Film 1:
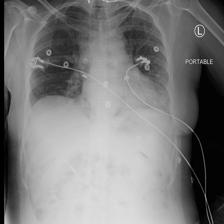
Frontal chest film.
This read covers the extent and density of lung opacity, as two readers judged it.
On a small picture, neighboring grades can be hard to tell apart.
Right lung: clear. Left lung: one reader saw mixed opacity, mostly ground-glass, involving 25–50%; the other saw ground-glass opacity, involving under 25%.
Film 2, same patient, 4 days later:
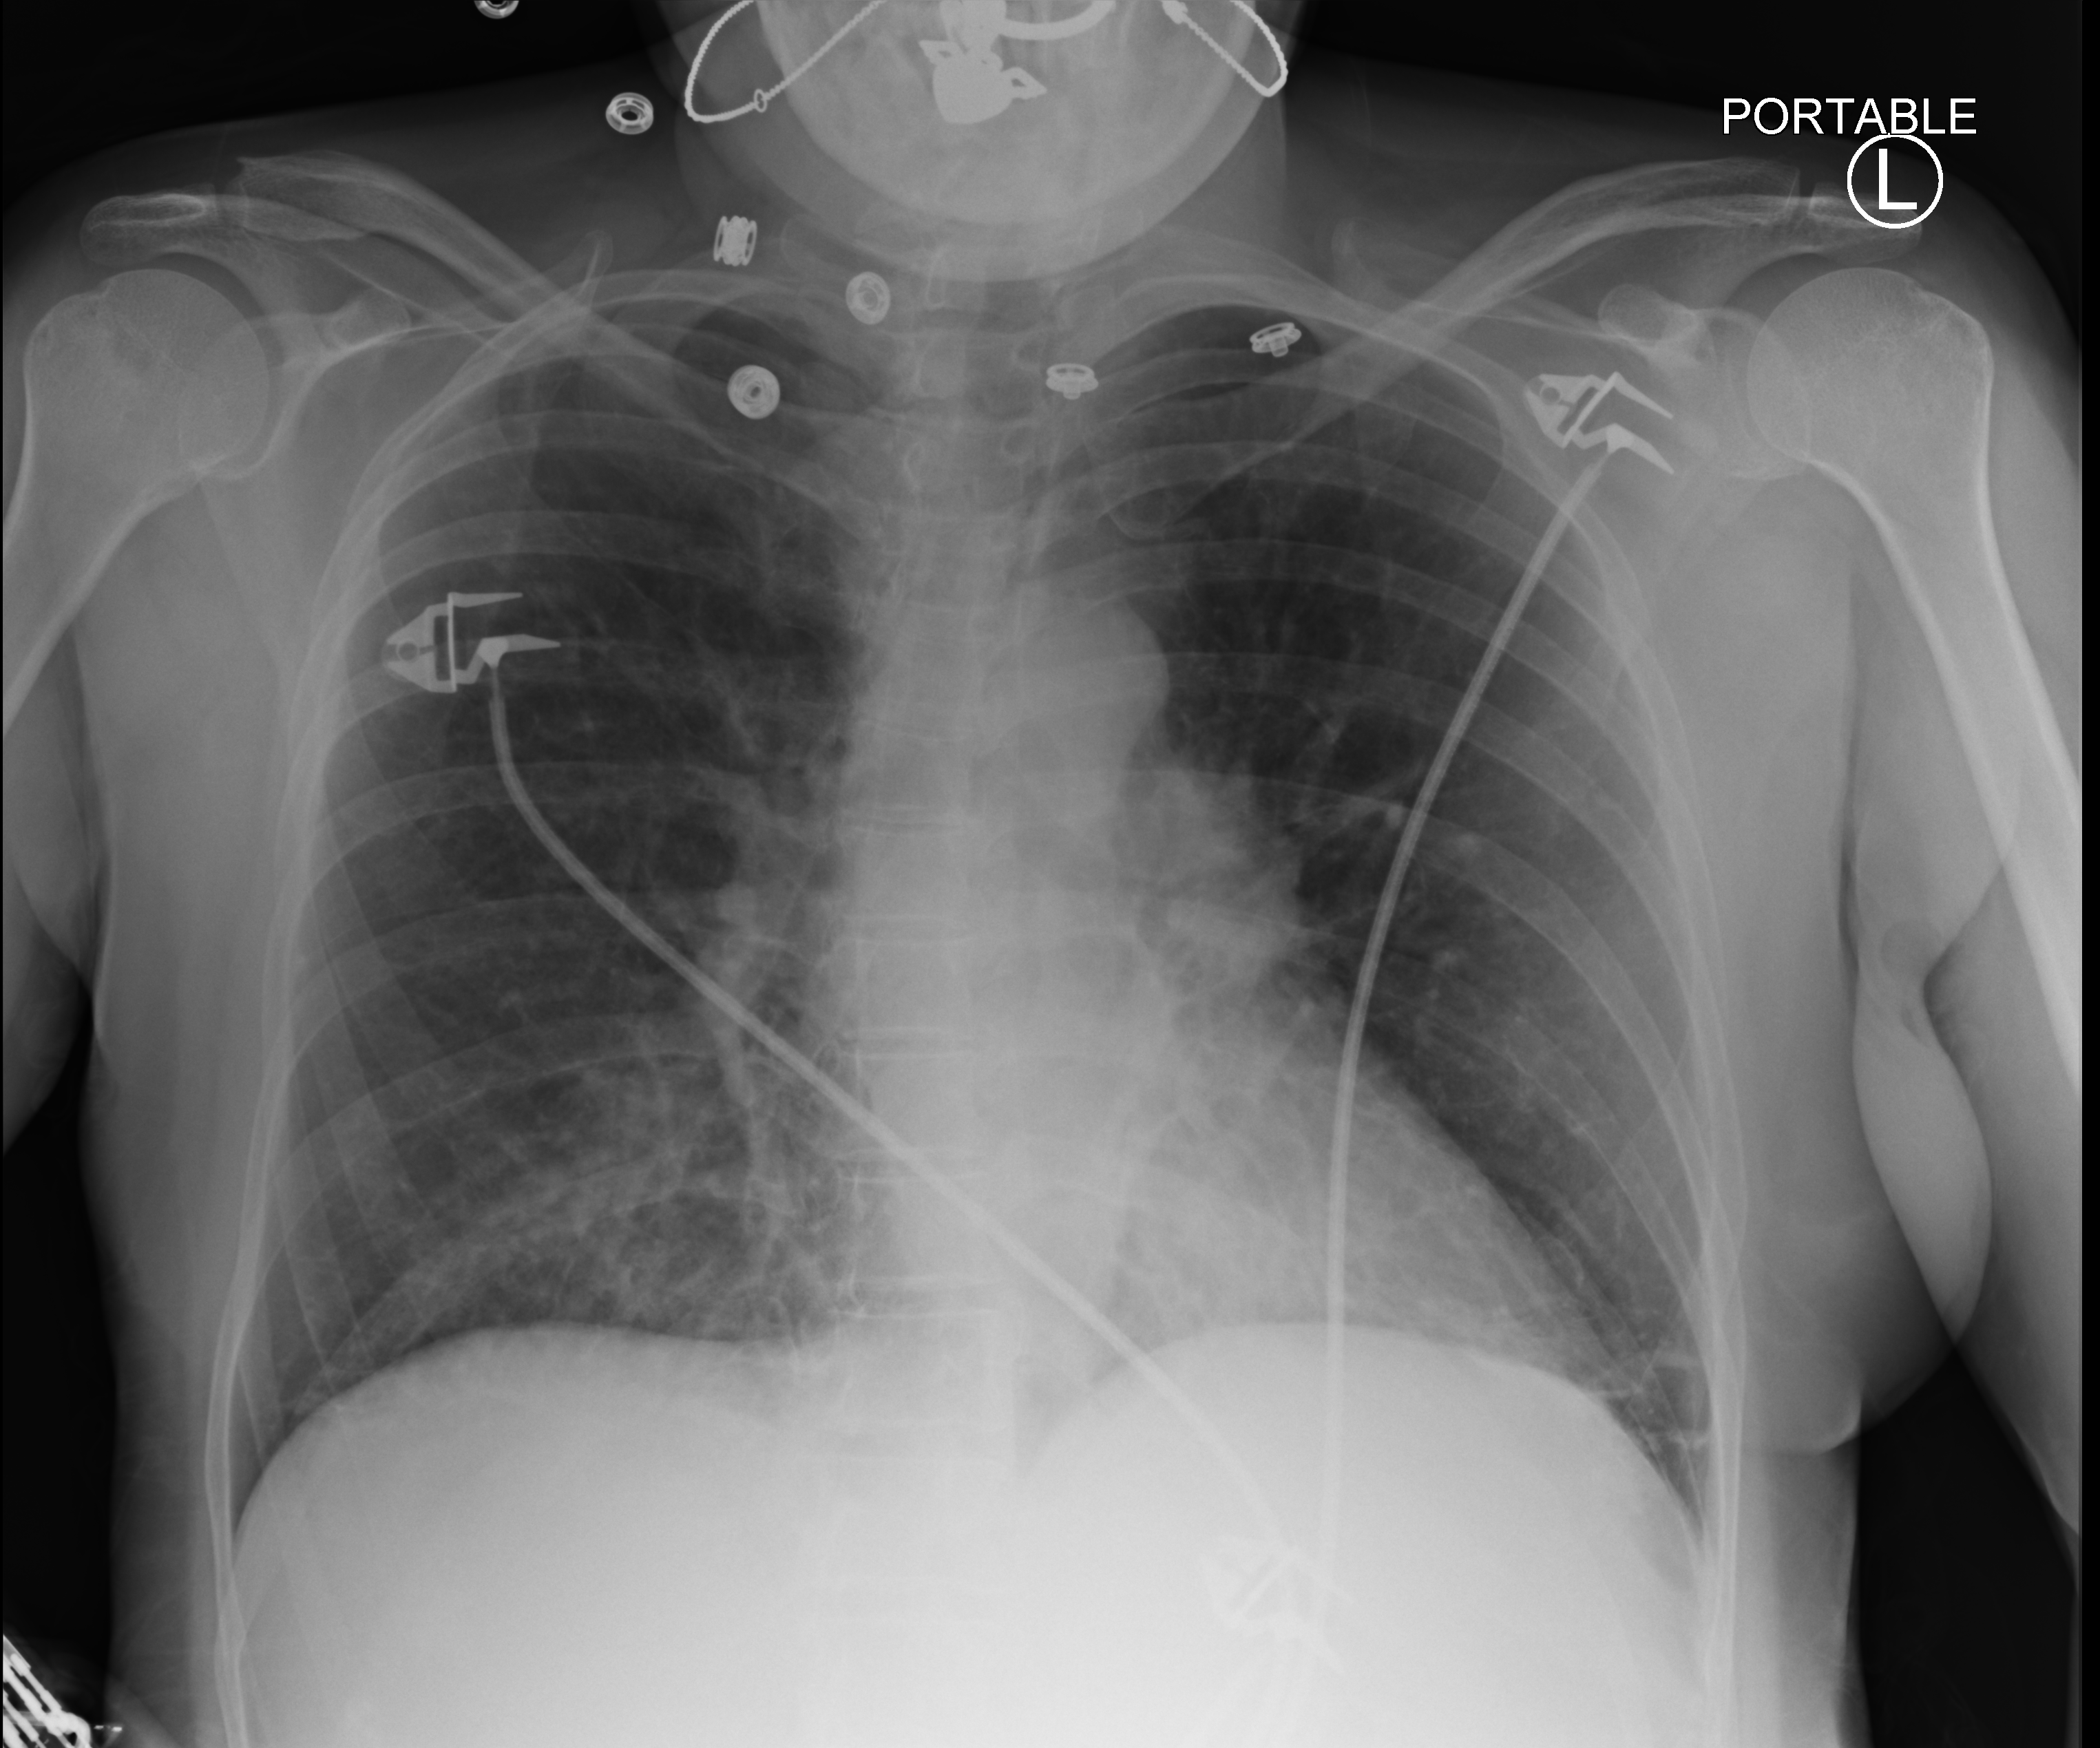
Right lung: ground-glass opacity, involving under 25%. Left lung: clear to one reader; ground-glass opacity involving under 25% to the other.
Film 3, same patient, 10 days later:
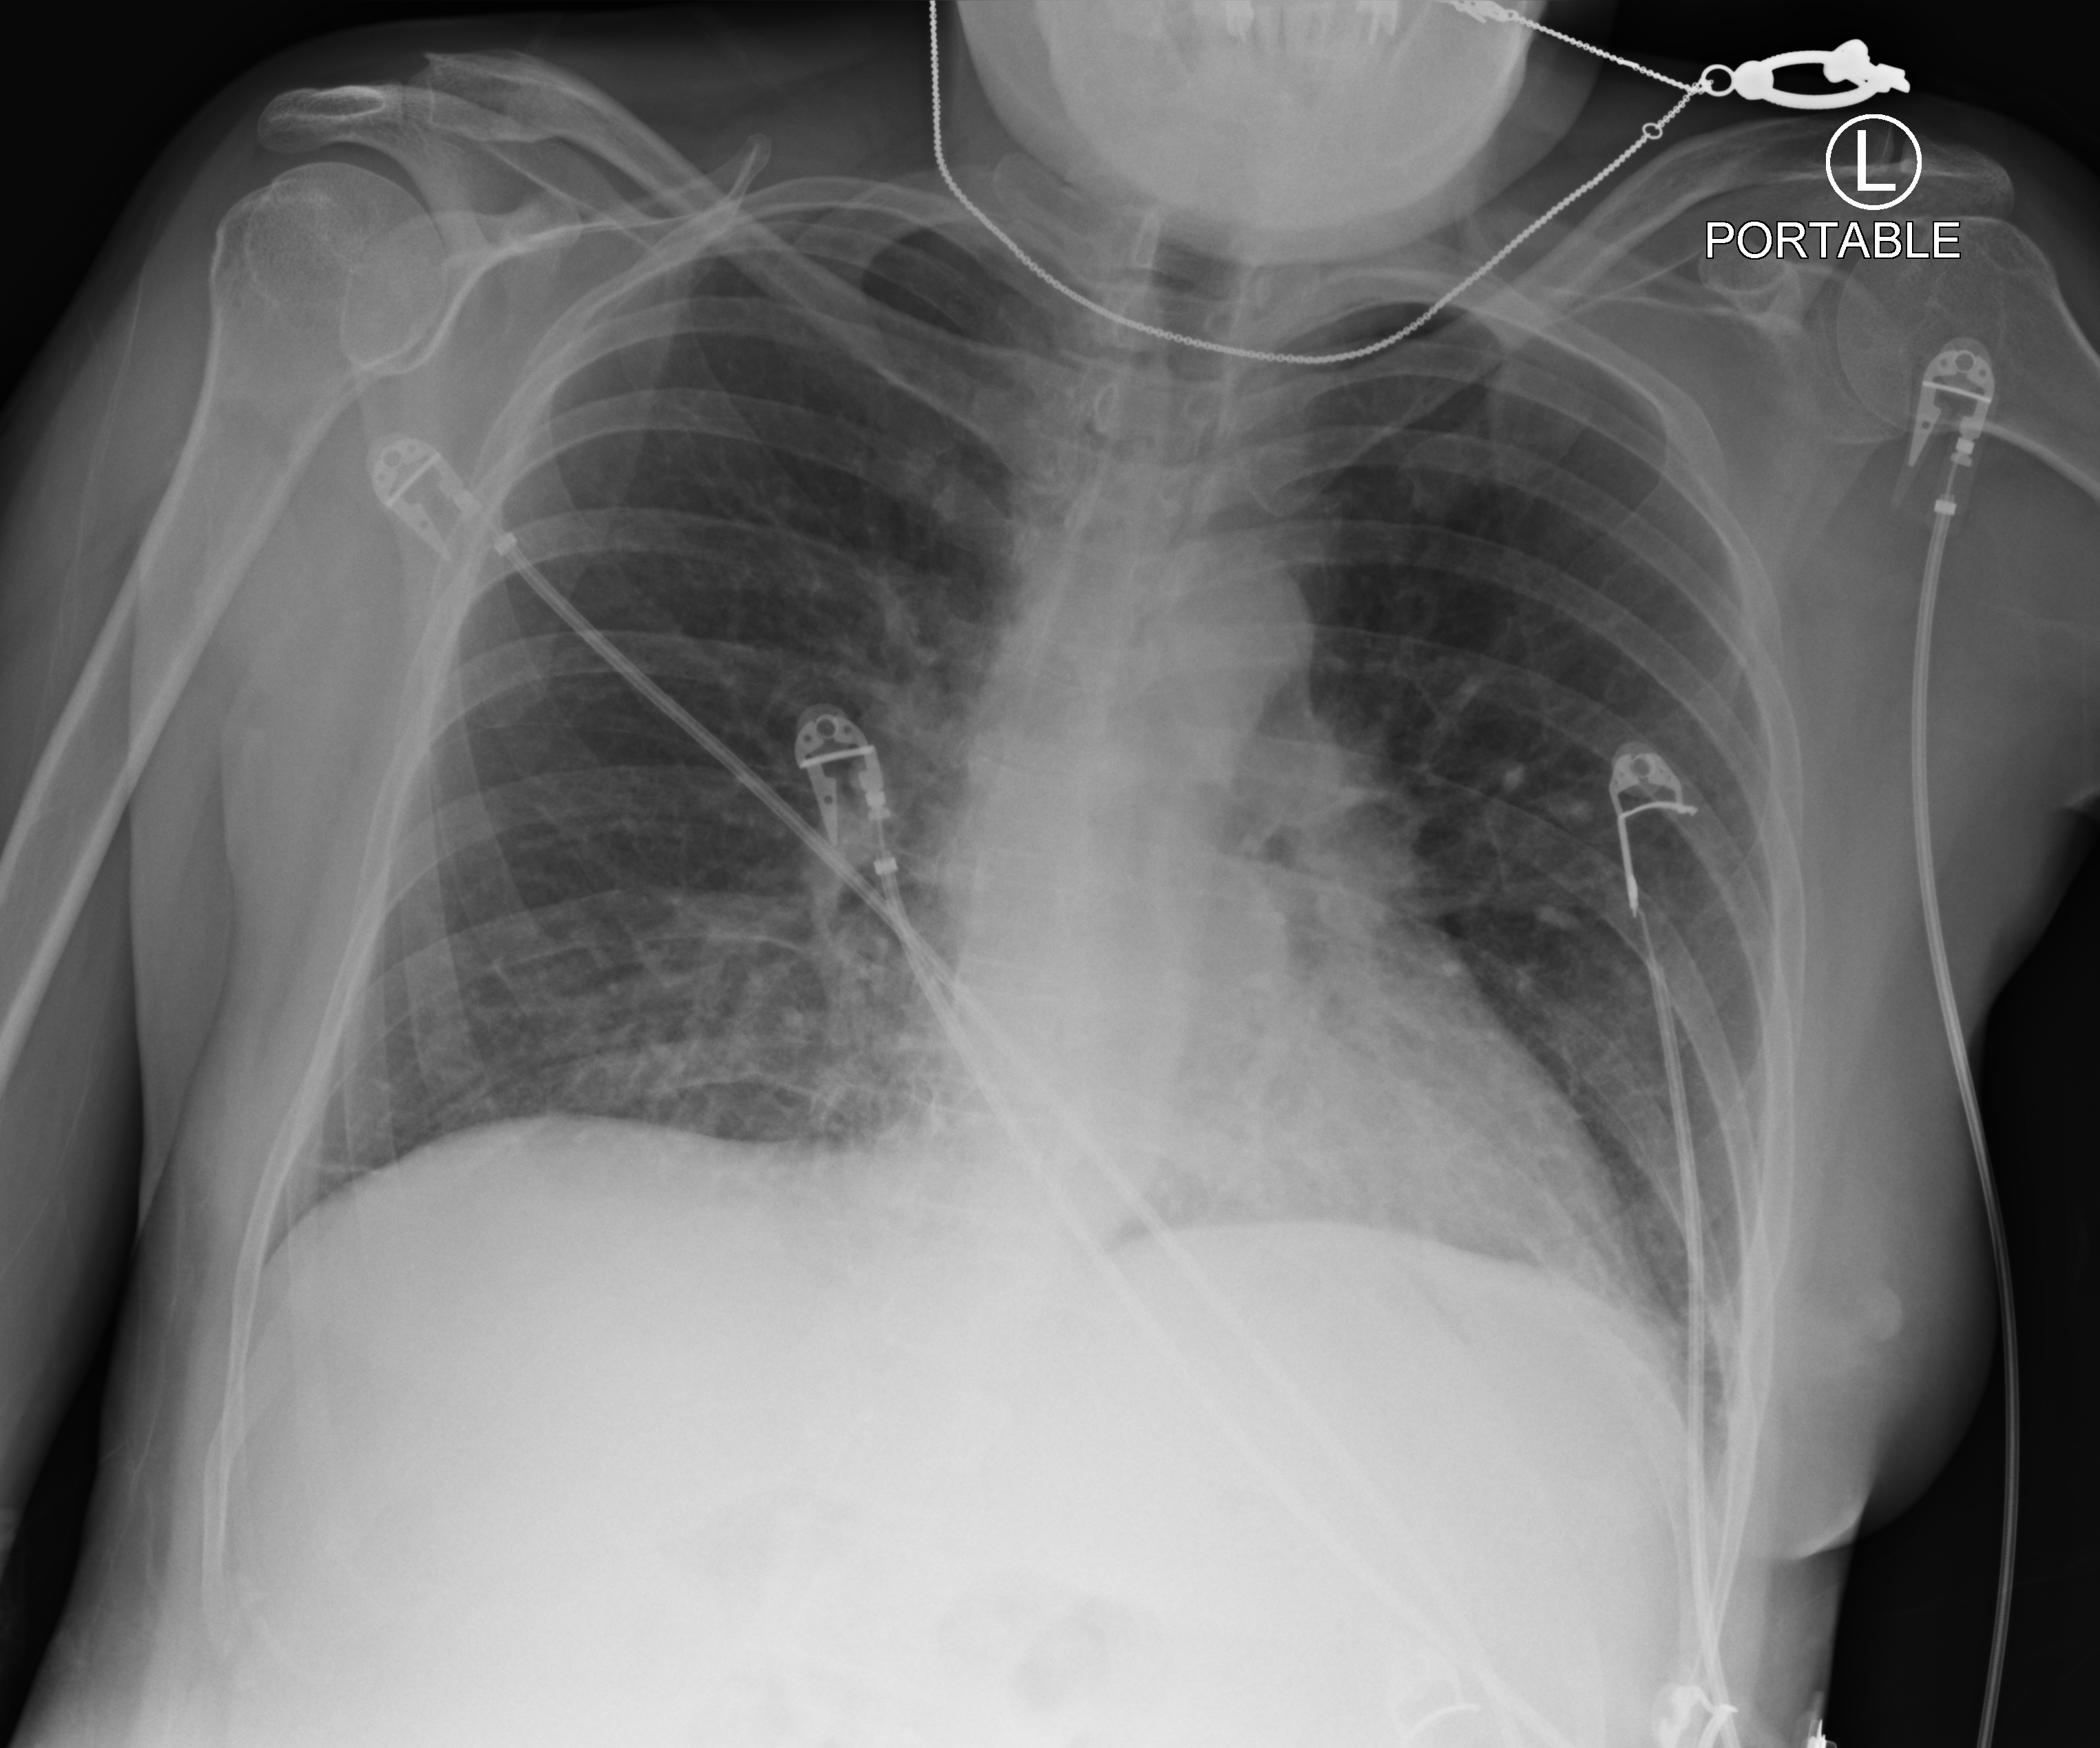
Right lung: ground-glass opacity, involving under 25%. Left lung: clear to one reader; ground-glass opacity involving under 25% to the other.
Mean total extent is 1.5 of 8 on both the first and the last film.